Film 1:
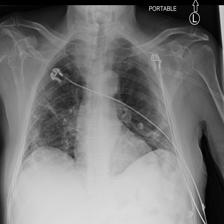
Frontal chest film.
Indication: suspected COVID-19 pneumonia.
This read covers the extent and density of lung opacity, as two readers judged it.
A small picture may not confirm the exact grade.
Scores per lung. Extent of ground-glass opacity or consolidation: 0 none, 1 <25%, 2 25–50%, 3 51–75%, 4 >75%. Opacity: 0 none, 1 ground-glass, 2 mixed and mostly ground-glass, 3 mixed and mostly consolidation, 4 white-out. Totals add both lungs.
{"reads": [{"right_extent": 3, "right_opacity": 2, "left_extent": 1, "left_opacity": 2}, {"right_extent": 3, "right_opacity": 2, "left_extent": 1, "left_opacity": 2}]}
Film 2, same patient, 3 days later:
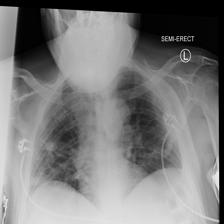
{"reads": [{"right_extent": 3, "right_opacity": 2, "left_extent": 1, "left_opacity": 2}, {"right_extent": 3, "right_opacity": 2, "left_extent": 1, "left_opacity": 2}]}
The first and last films have the same mean total extent, 4 of 8.